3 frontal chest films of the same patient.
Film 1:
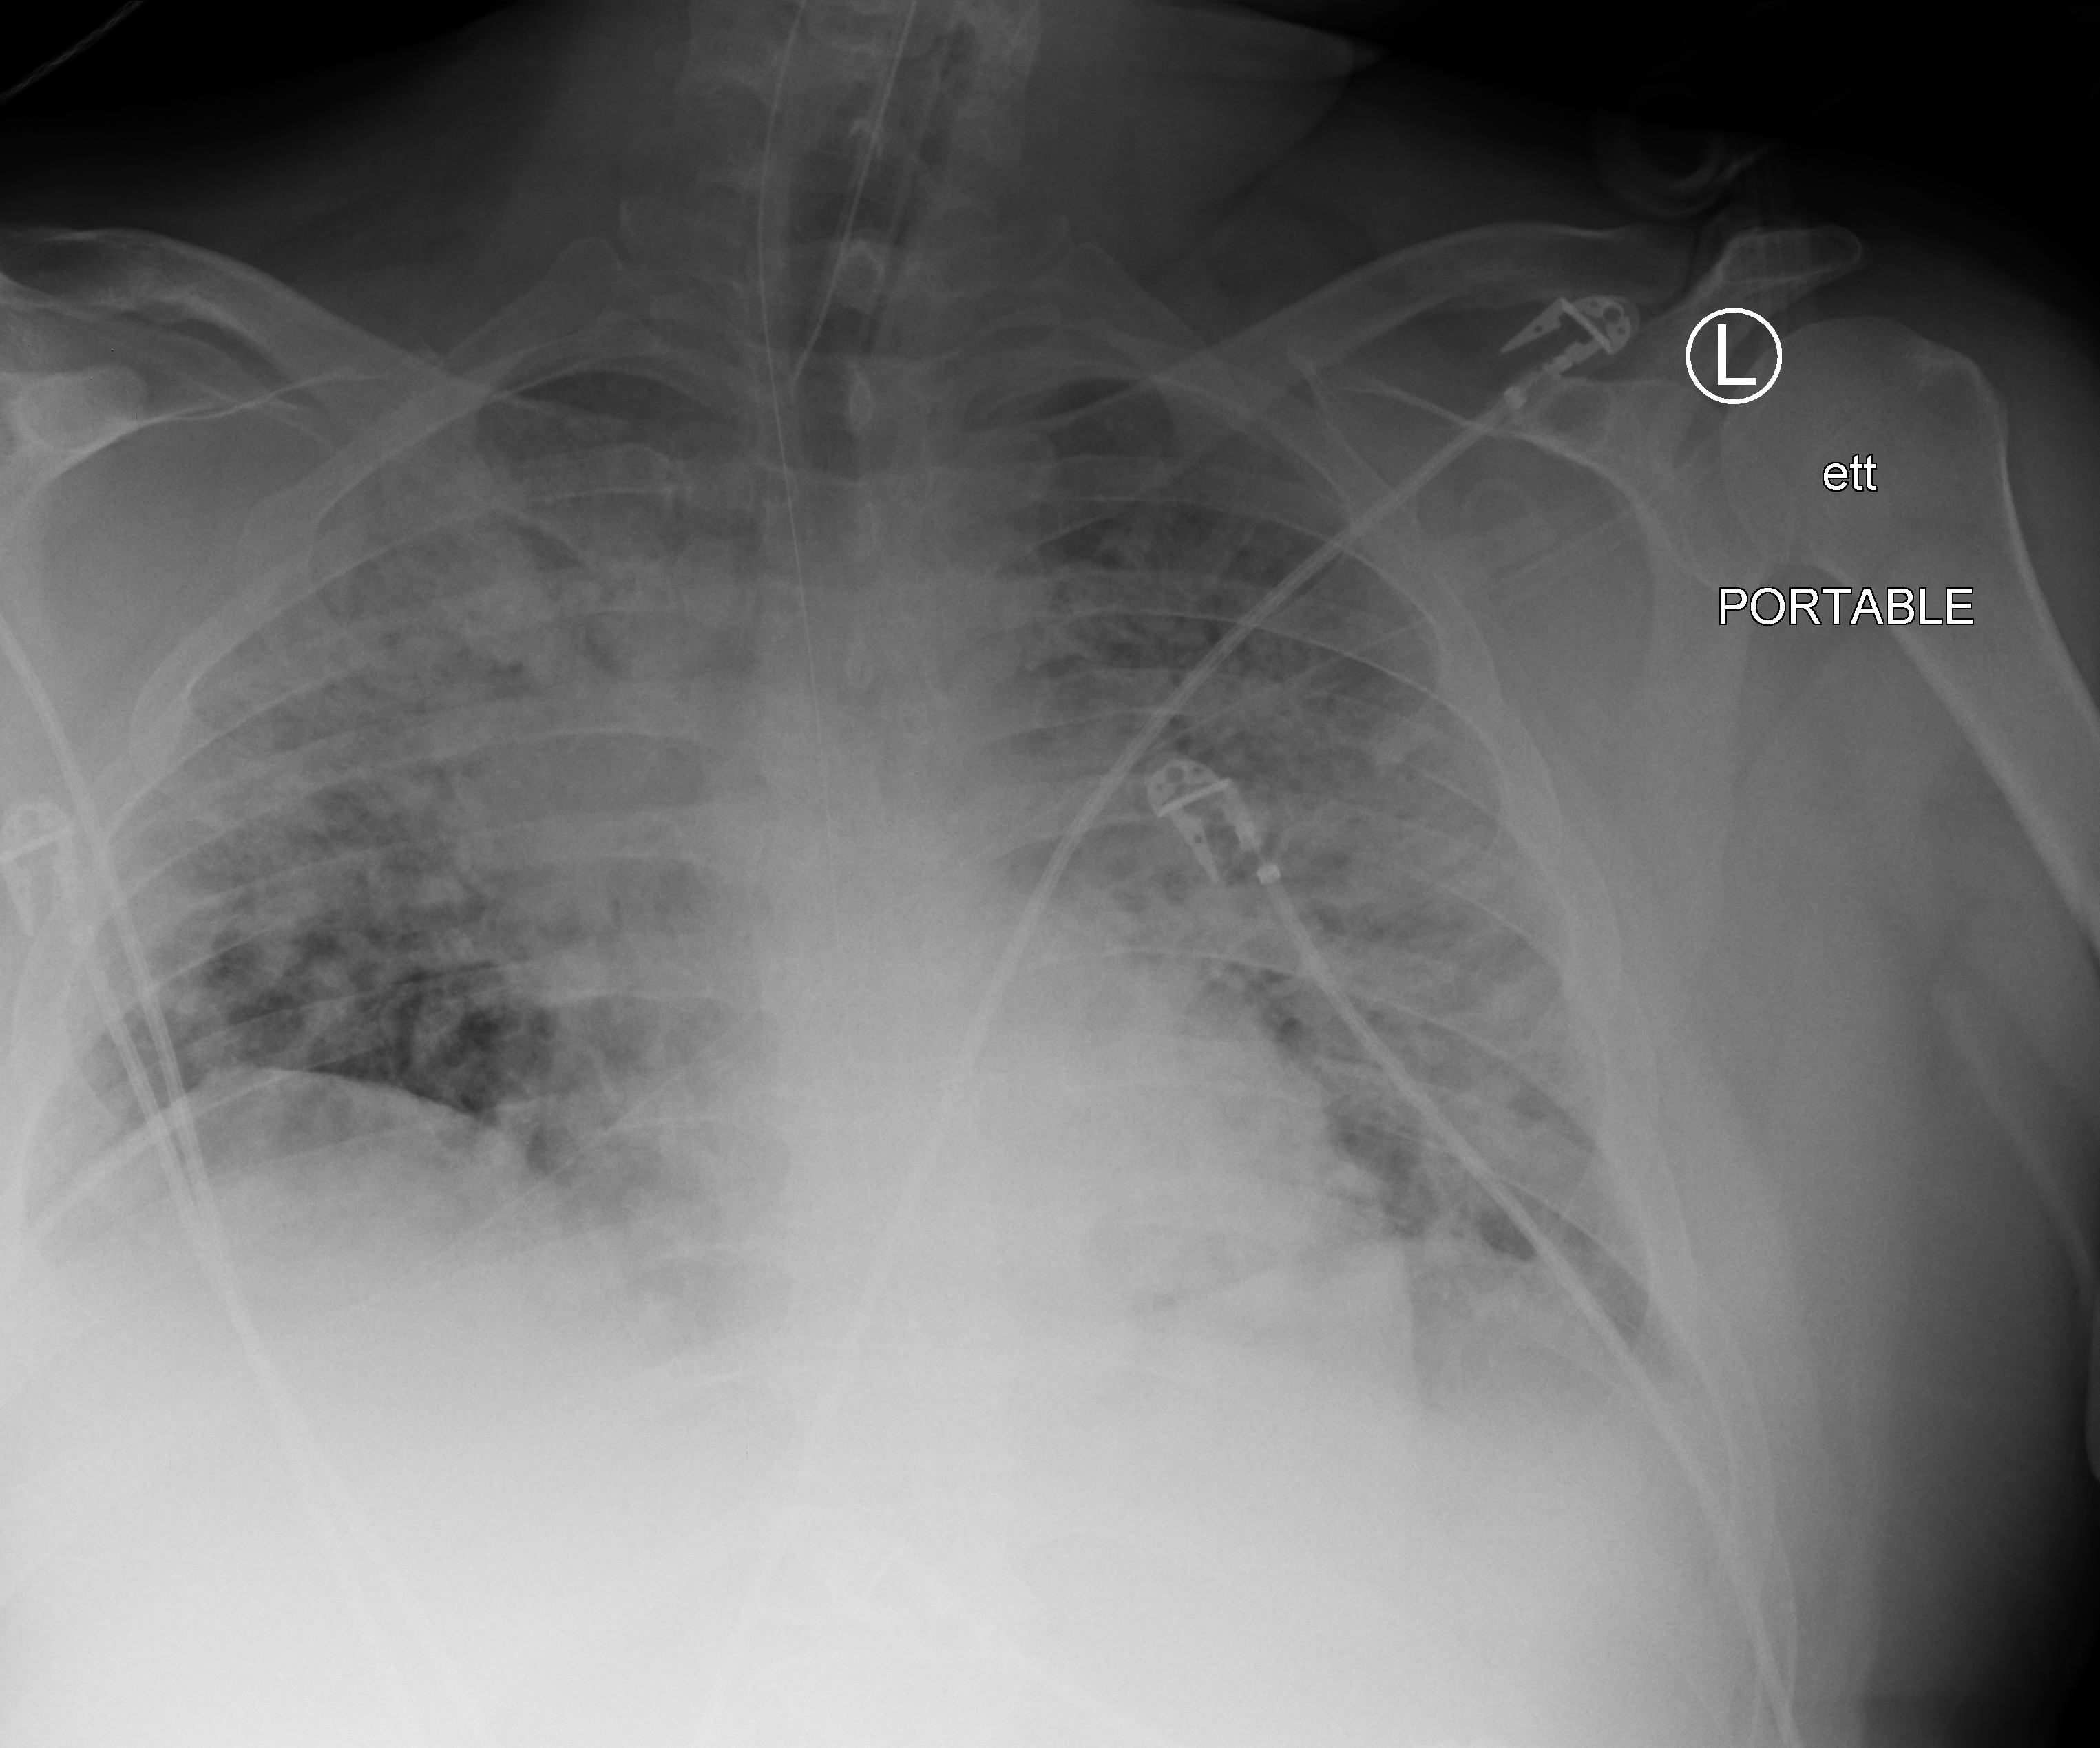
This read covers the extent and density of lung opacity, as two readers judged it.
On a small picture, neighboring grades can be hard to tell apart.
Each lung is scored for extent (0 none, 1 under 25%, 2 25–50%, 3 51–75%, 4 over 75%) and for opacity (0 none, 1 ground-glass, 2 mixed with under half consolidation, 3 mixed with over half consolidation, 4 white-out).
Reader 1: extent right 4, left 4 (total 8); opacity right 3, left 3 (total 6).
Reader 2: extent right 4, left 4 (total 8); opacity right 3, left 3 (total 6).
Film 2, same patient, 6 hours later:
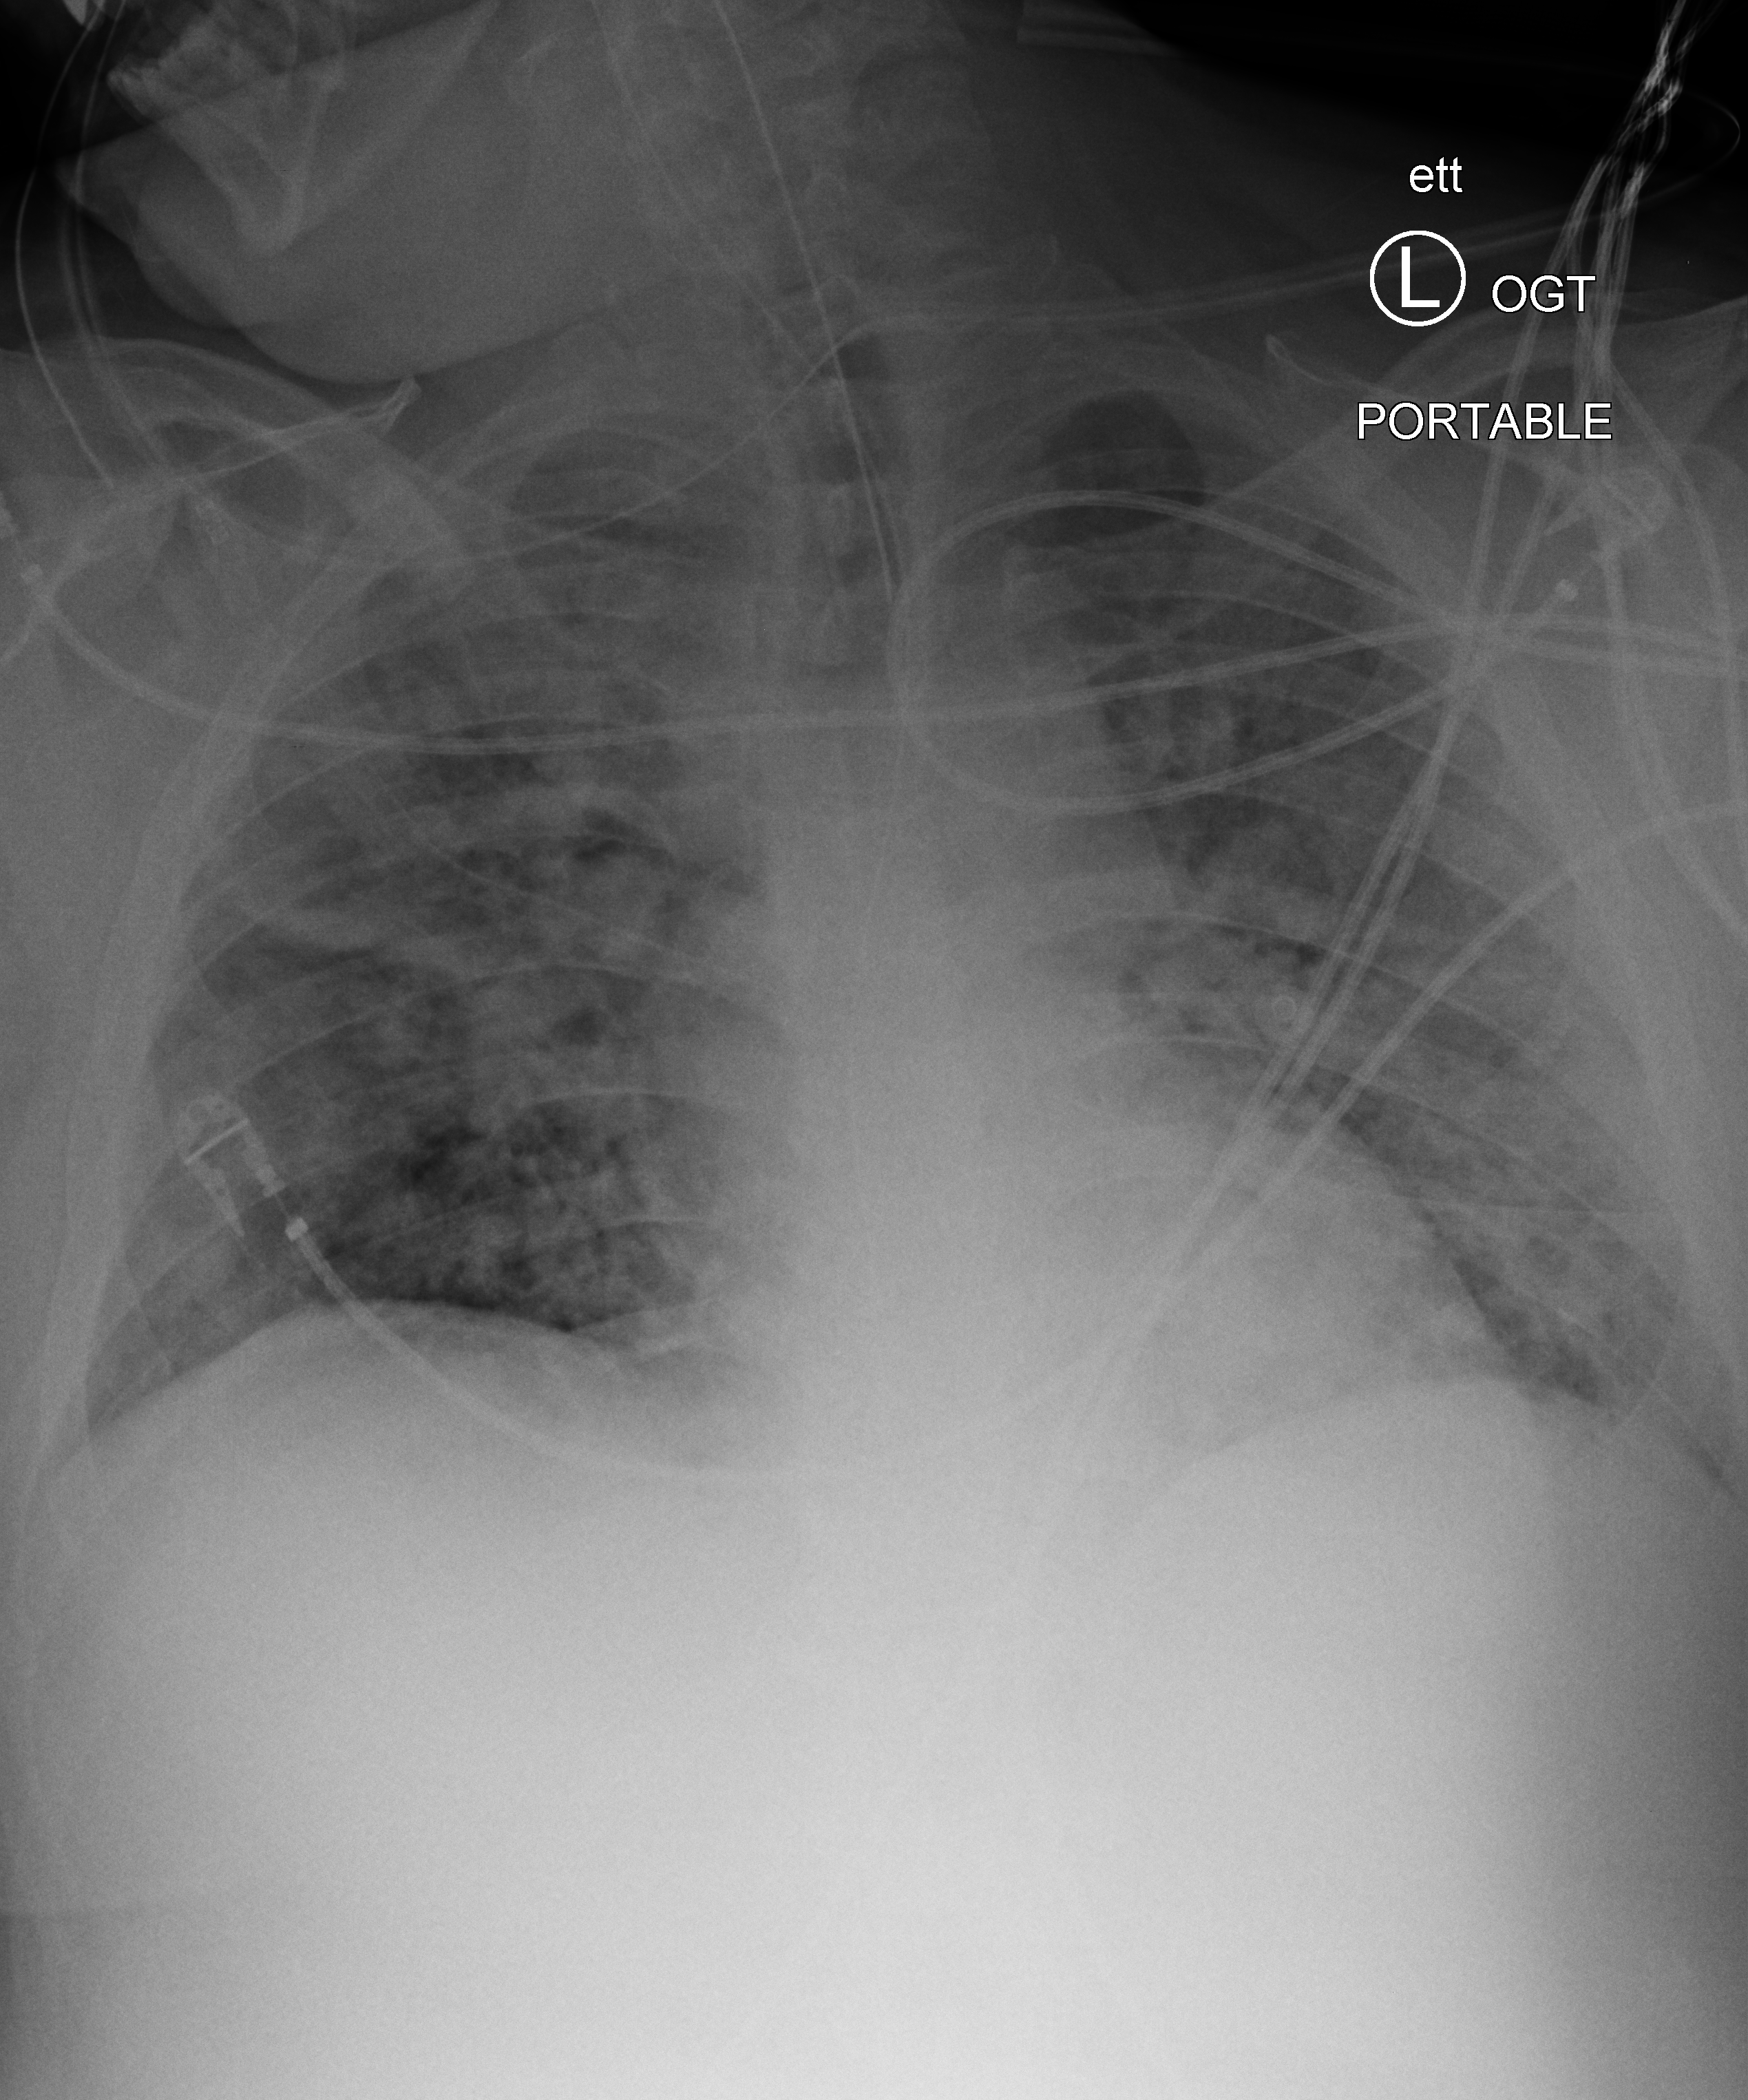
Reader 1: extent right 4, left 4 (total 8); opacity right 3, left 3 (total 6).
Reader 2: extent right 4, left 4 (total 8); opacity right 2, left 2 (total 4).
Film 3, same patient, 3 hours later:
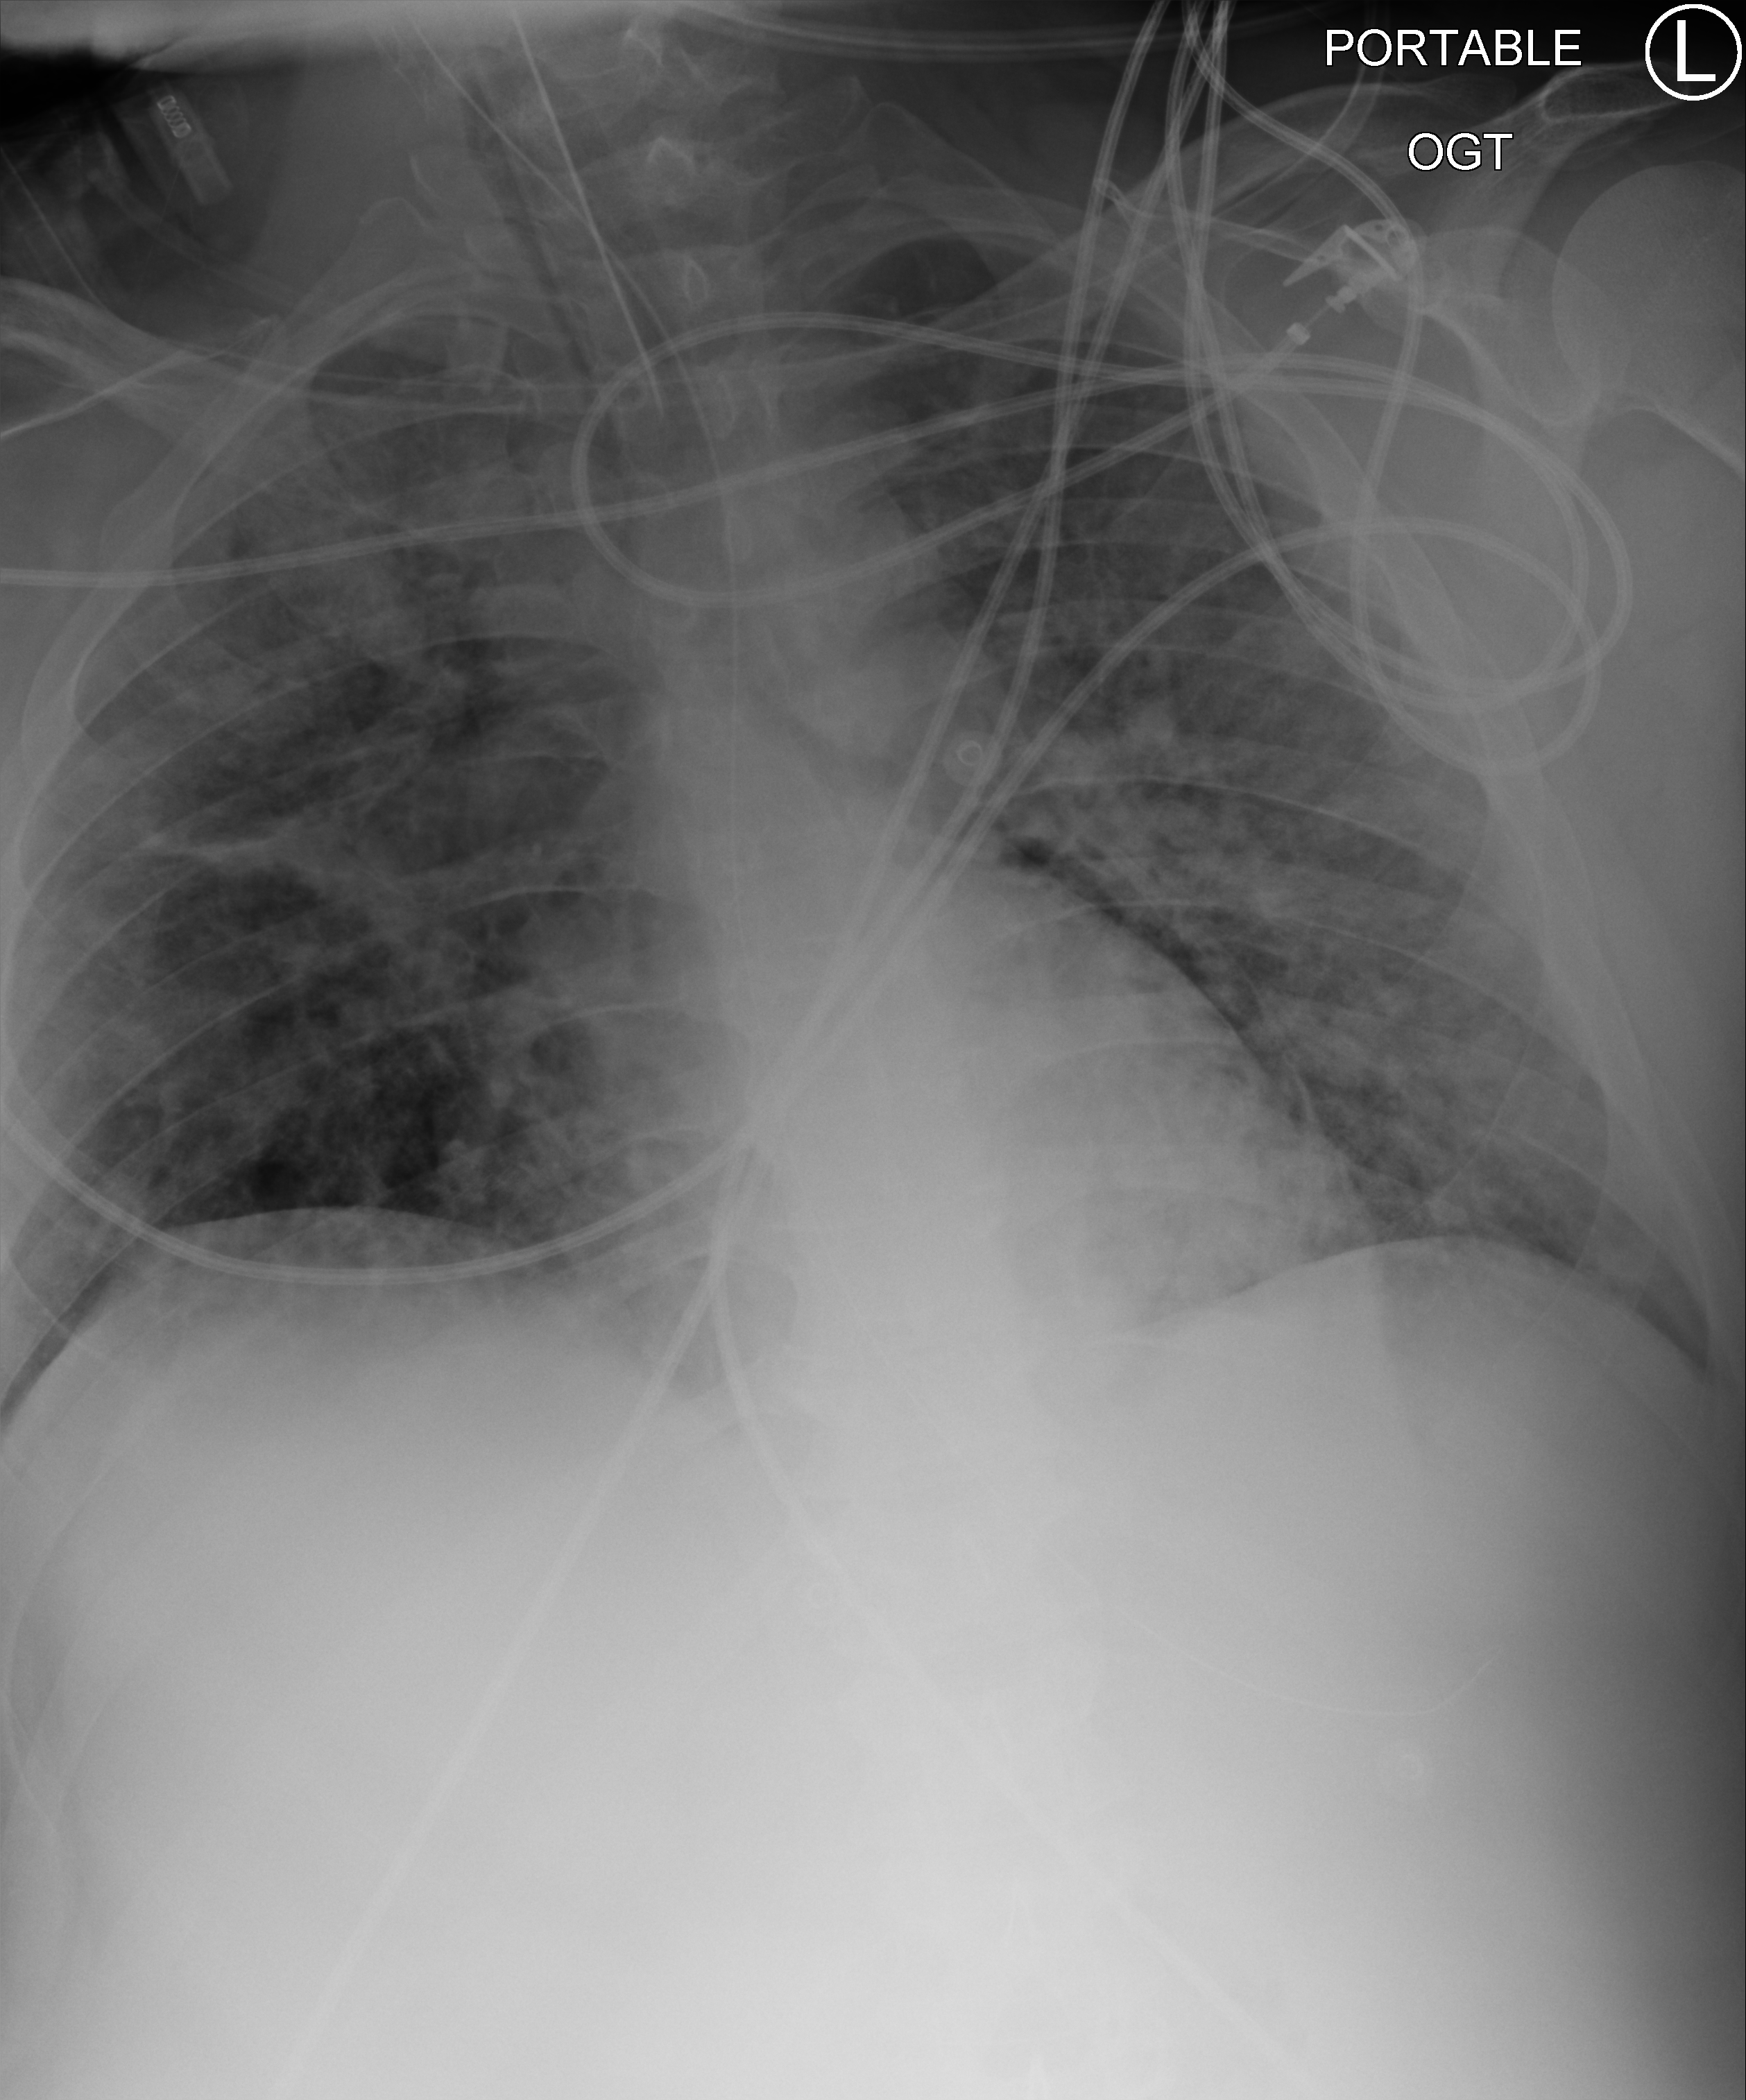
Reader 1: extent right 4, left 4 (total 8); opacity right 3, left 3 (total 6).
Reader 2: extent right 4, left 4 (total 8); opacity right 3, left 3 (total 6).
Mean total extent is 8 of 8 on both the first and the last film.